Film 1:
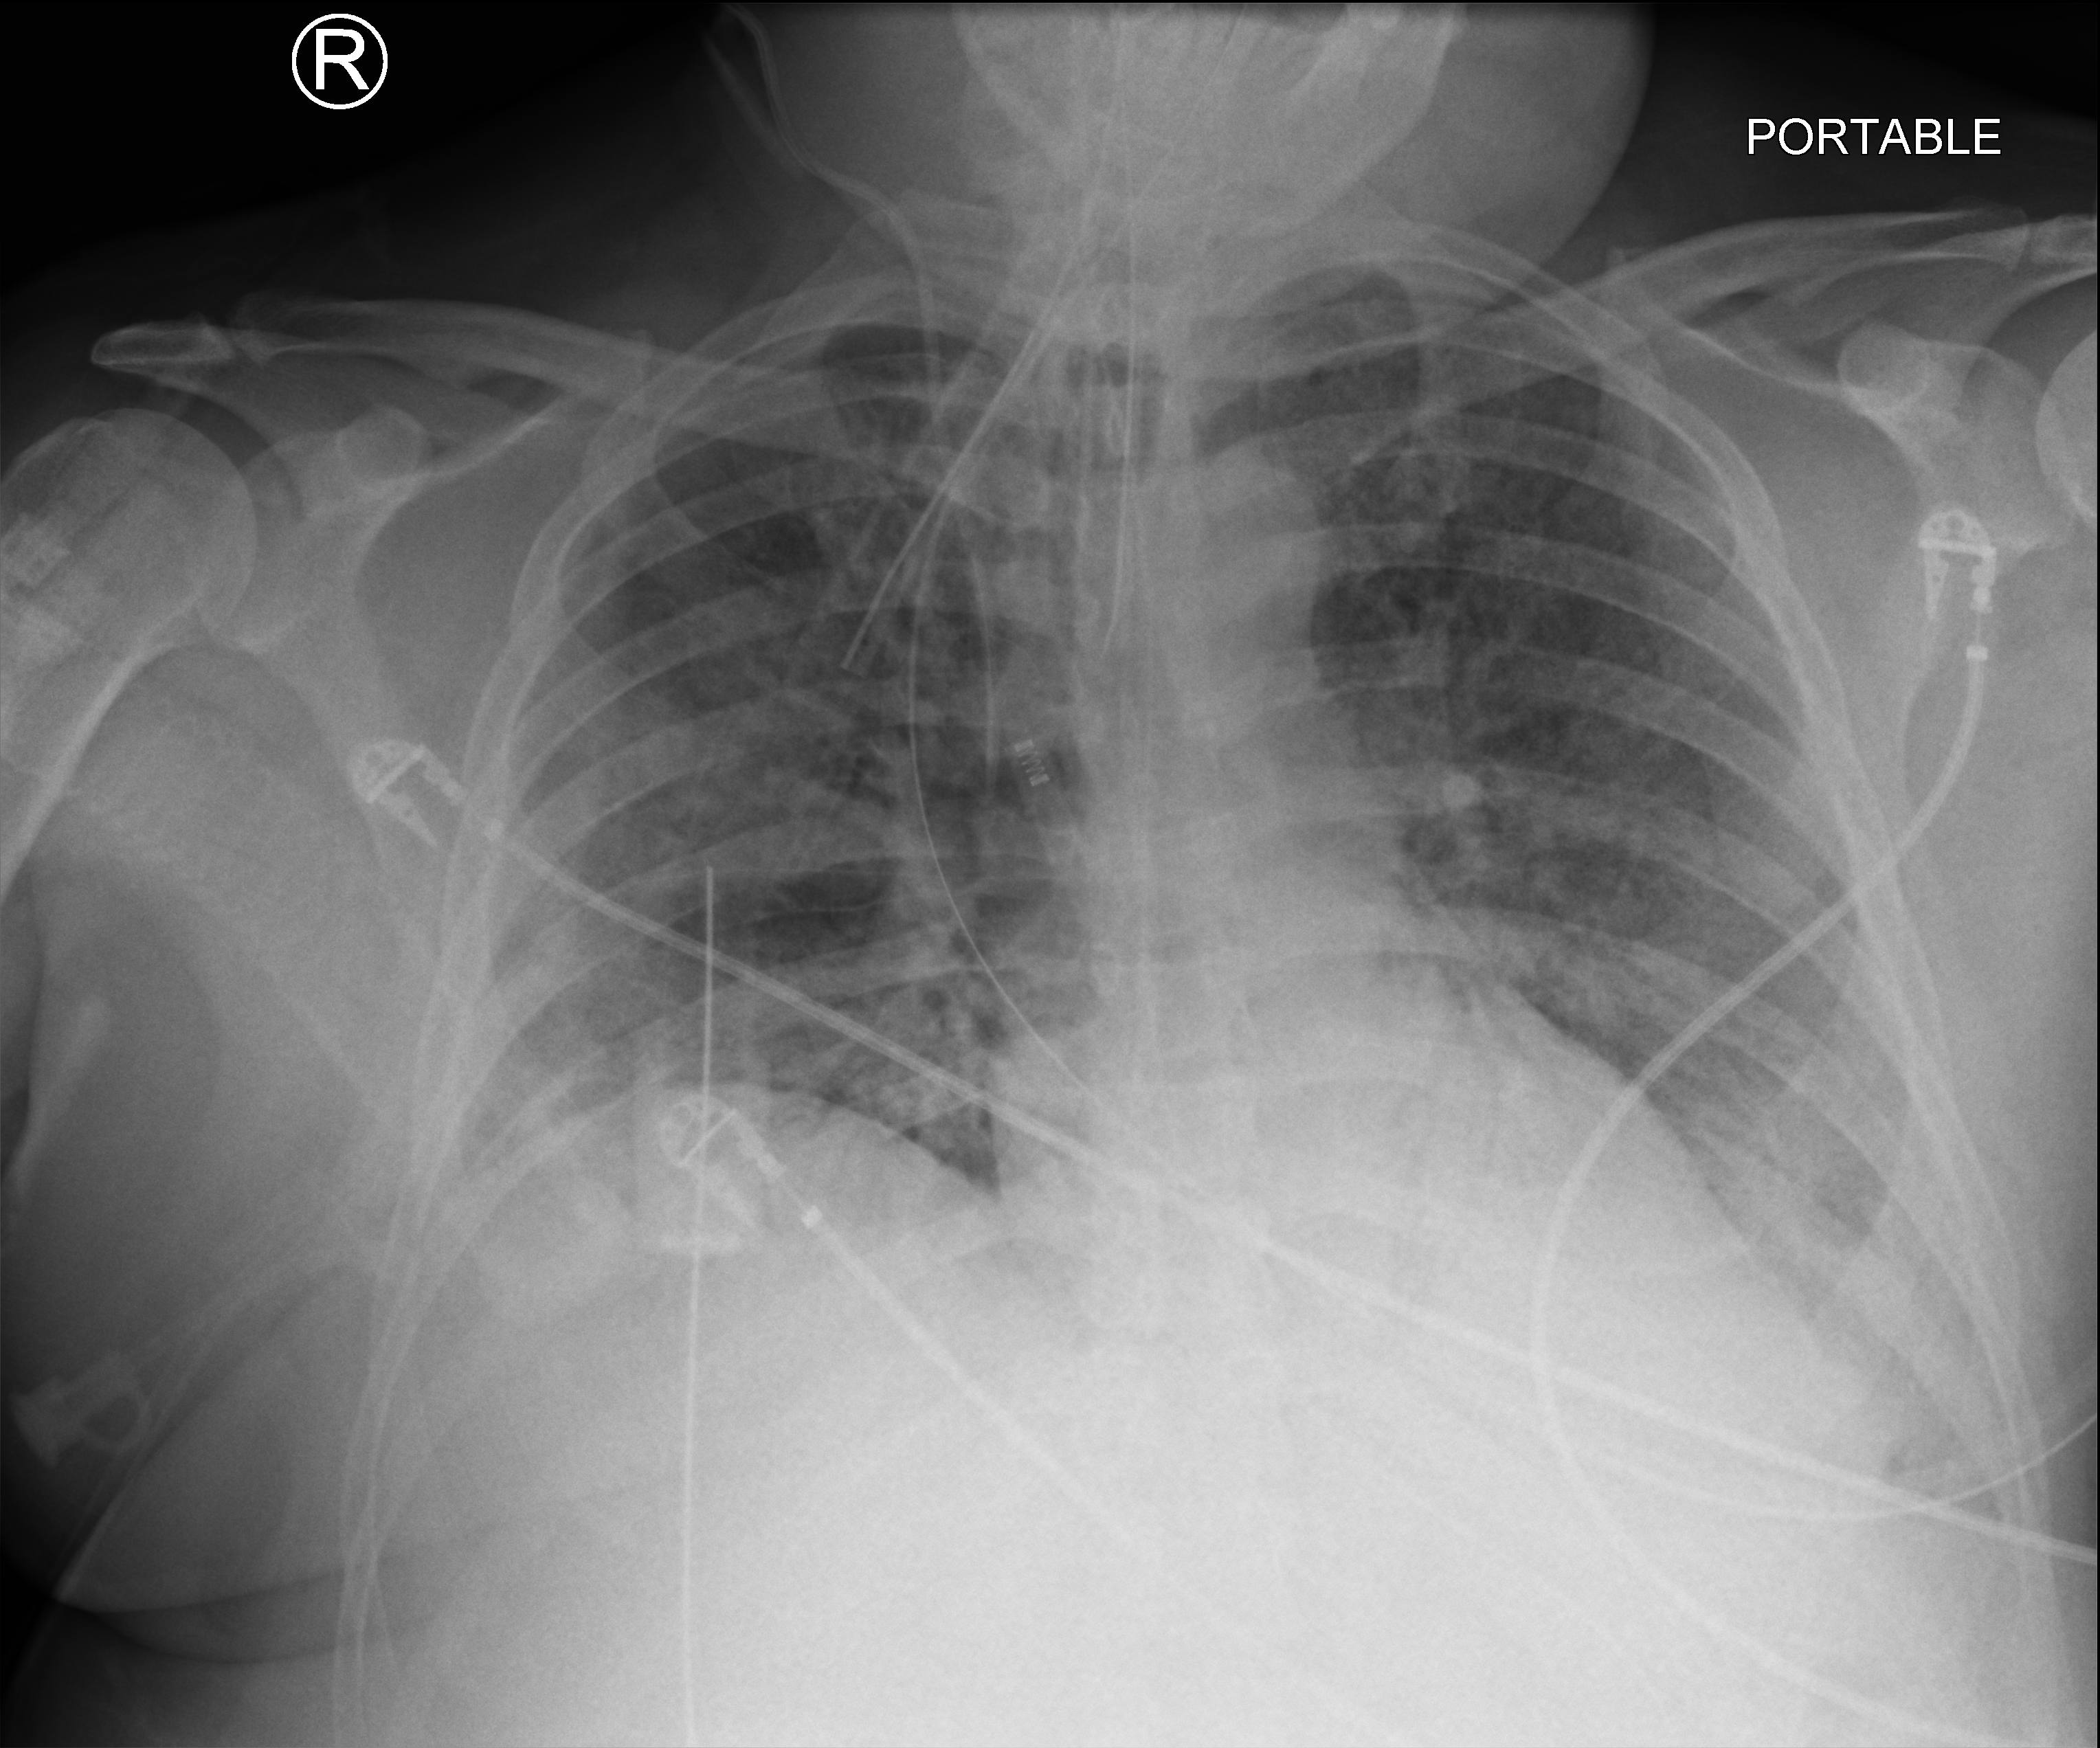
Frontal chest radiograph.
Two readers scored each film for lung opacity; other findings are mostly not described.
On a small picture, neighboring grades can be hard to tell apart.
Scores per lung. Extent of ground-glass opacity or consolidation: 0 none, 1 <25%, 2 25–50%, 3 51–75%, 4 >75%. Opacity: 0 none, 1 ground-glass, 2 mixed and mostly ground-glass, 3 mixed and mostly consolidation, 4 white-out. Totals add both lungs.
{"reads": [{"right_extent": 3, "right_opacity": 2, "left_extent": 3, "left_opacity": 2}, {"right_extent": 1, "right_opacity": 2, "left_extent": 3, "left_opacity": 2}]}
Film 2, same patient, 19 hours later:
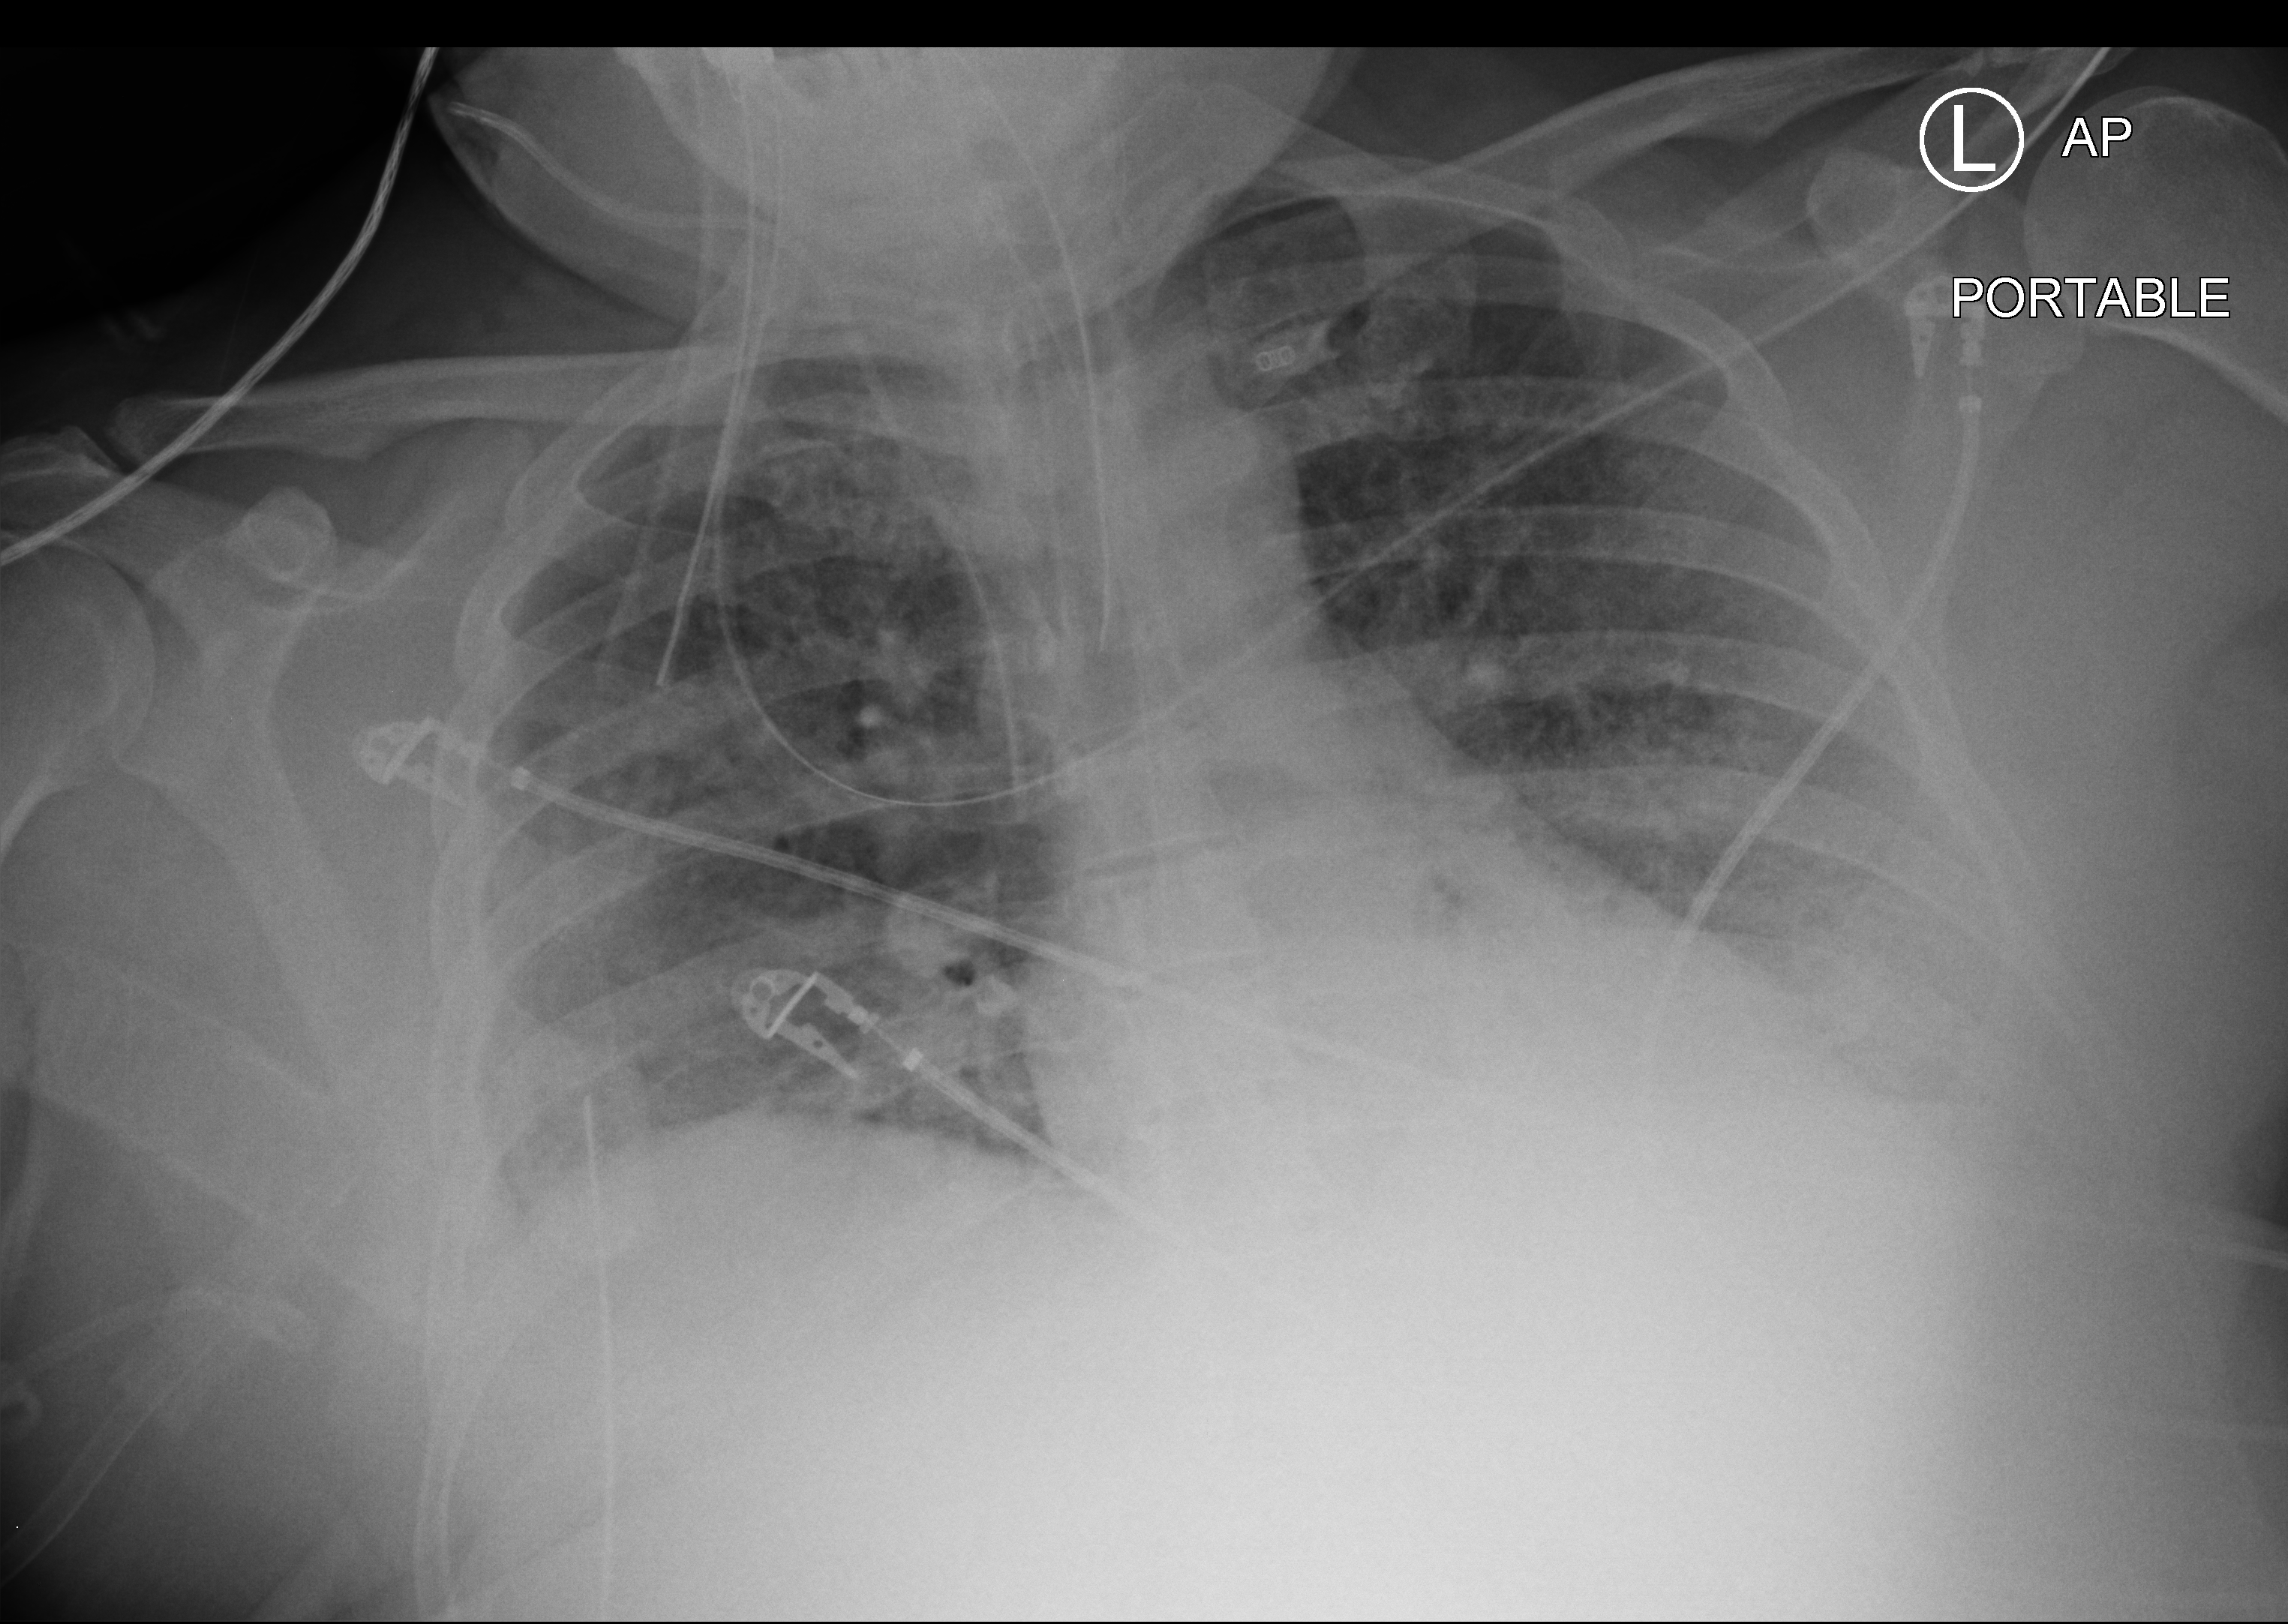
{"reads": [{"right_extent": 3, "right_opacity": 2, "left_extent": 3, "left_opacity": 2}, {"right_extent": 3, "right_opacity": 1, "left_extent": 3, "left_opacity": 2}]}
Mean total extent rose from 5 of 8 on the first film to 6 on the last.